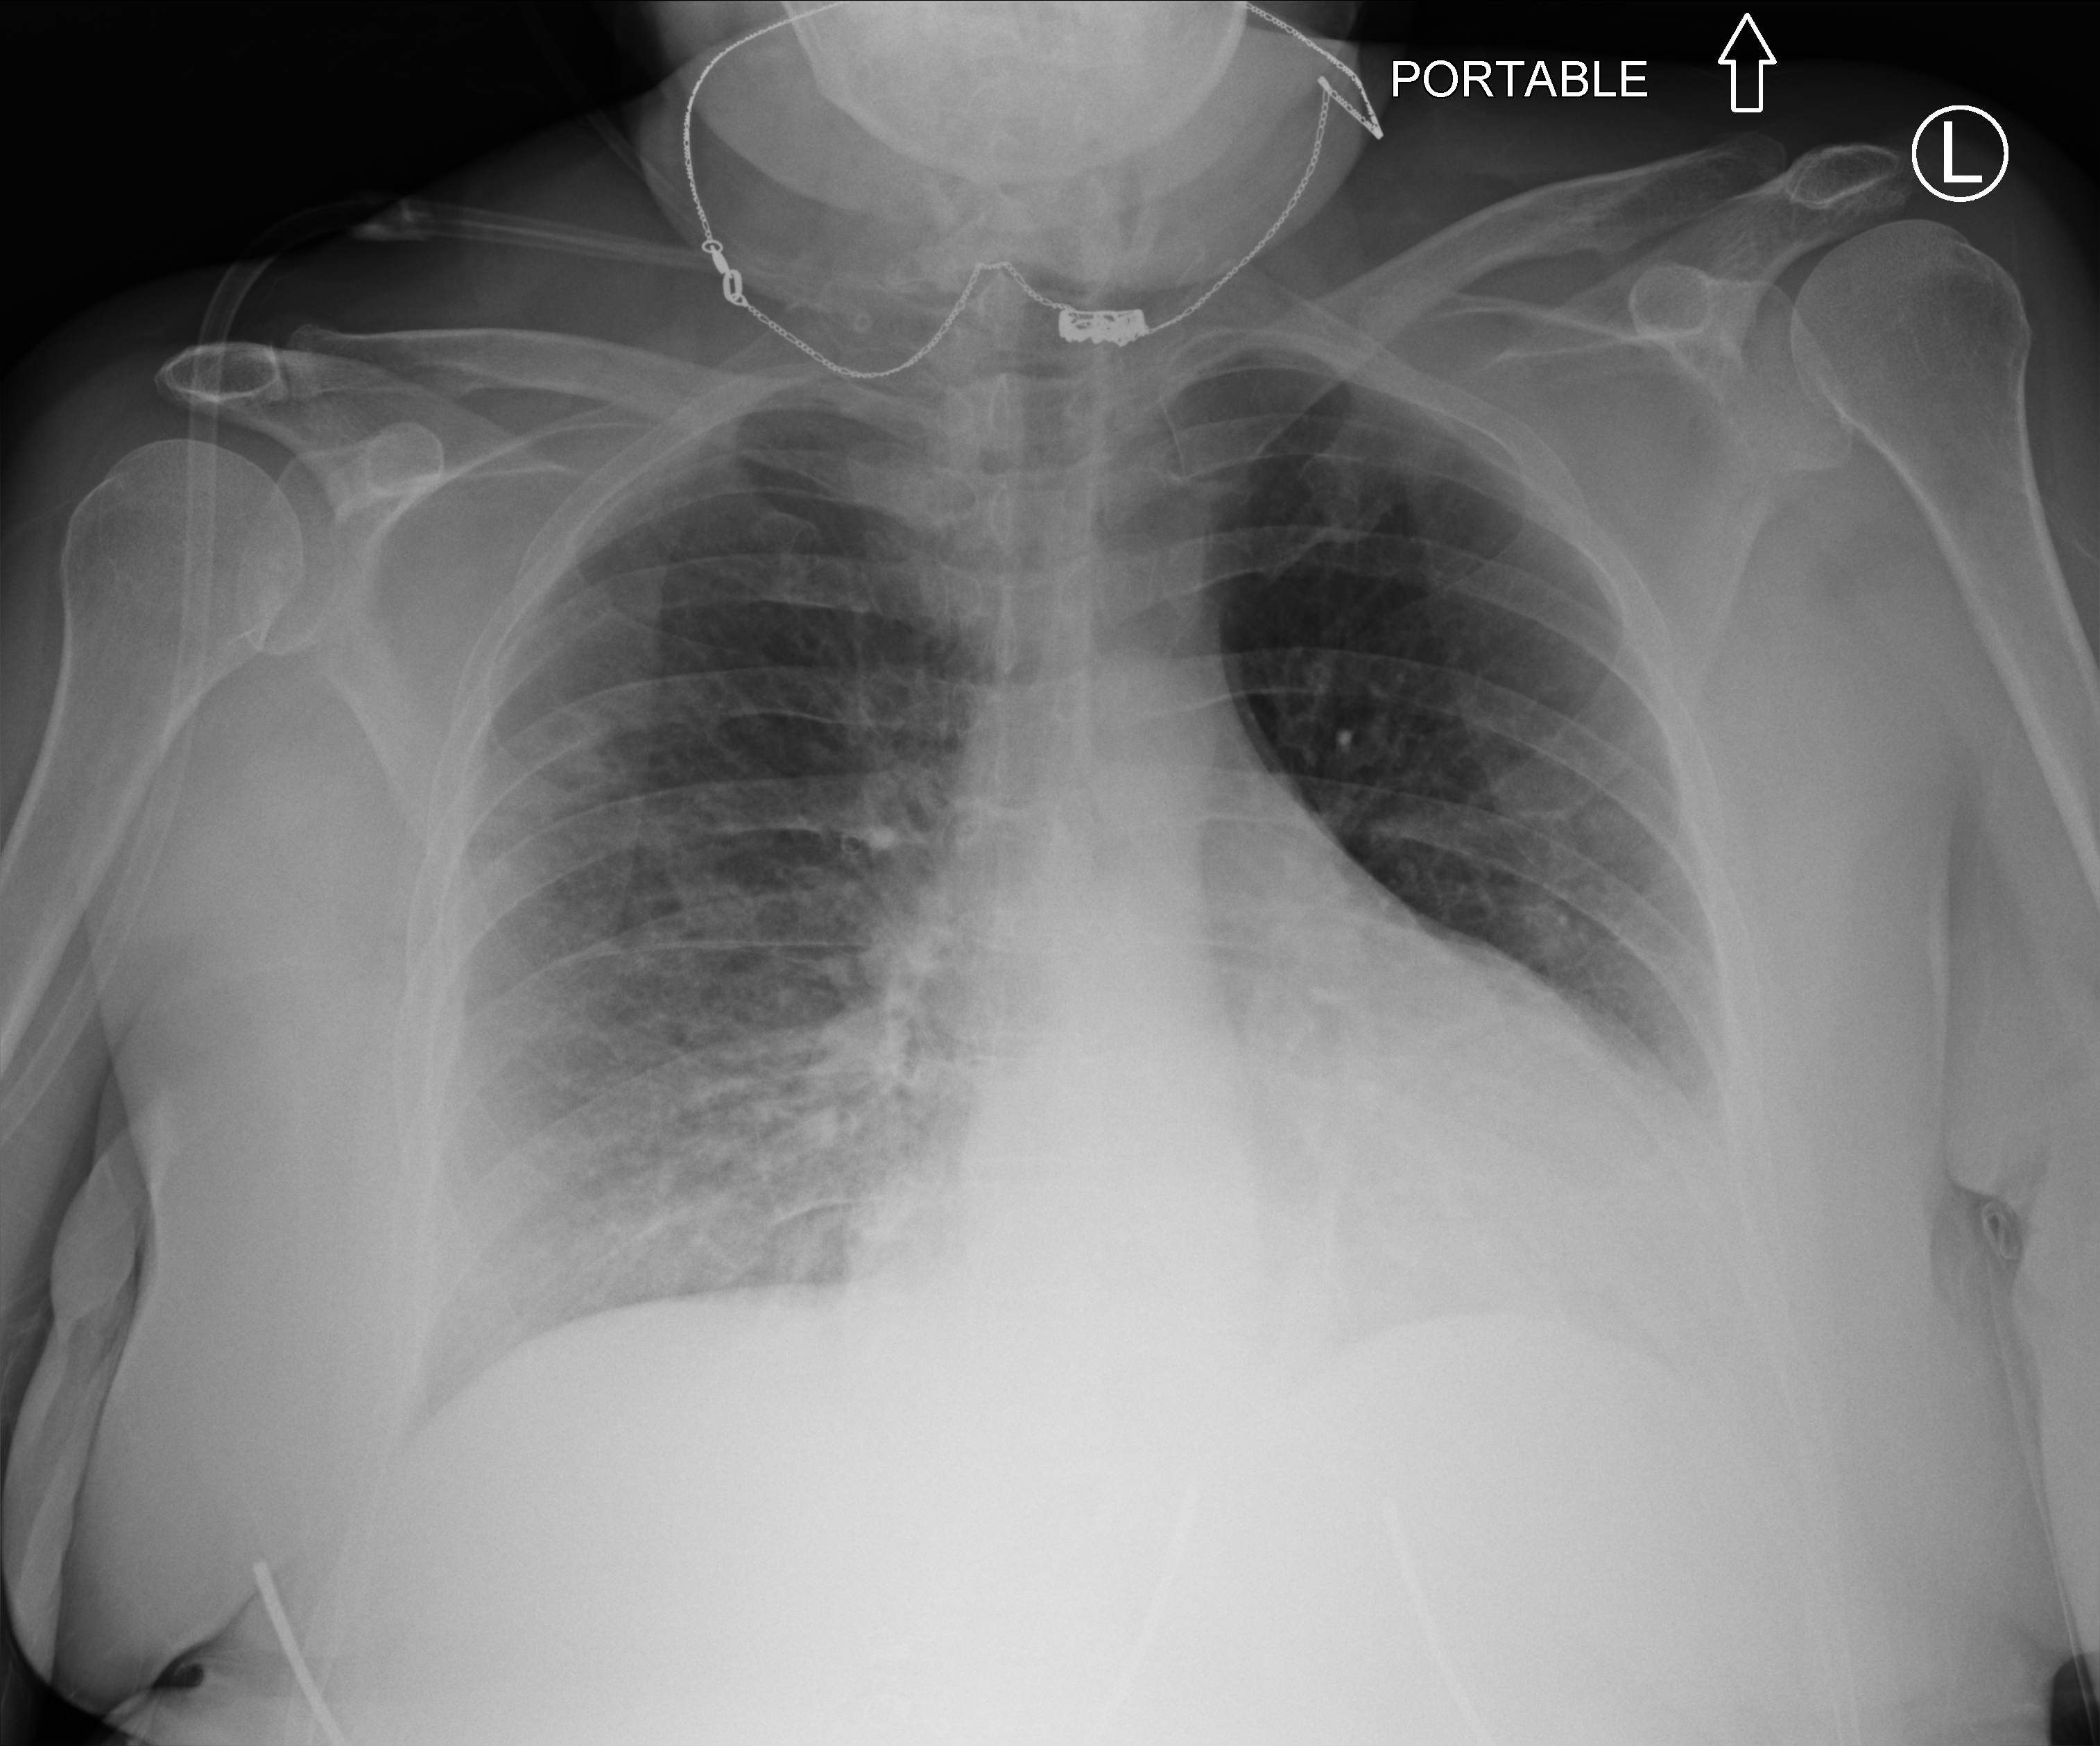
Frontal chest film.
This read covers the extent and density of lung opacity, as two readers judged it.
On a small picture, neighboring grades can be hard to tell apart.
Right lung: one reader saw mixed opacity, mostly ground-glass, involving 25–50%; the other saw ground-glass opacity, involving 25–50%. Left lung: one reader saw mixed opacity, mostly ground-glass, involving 25–50%; the other saw ground-glass opacity, involving 25–50%.